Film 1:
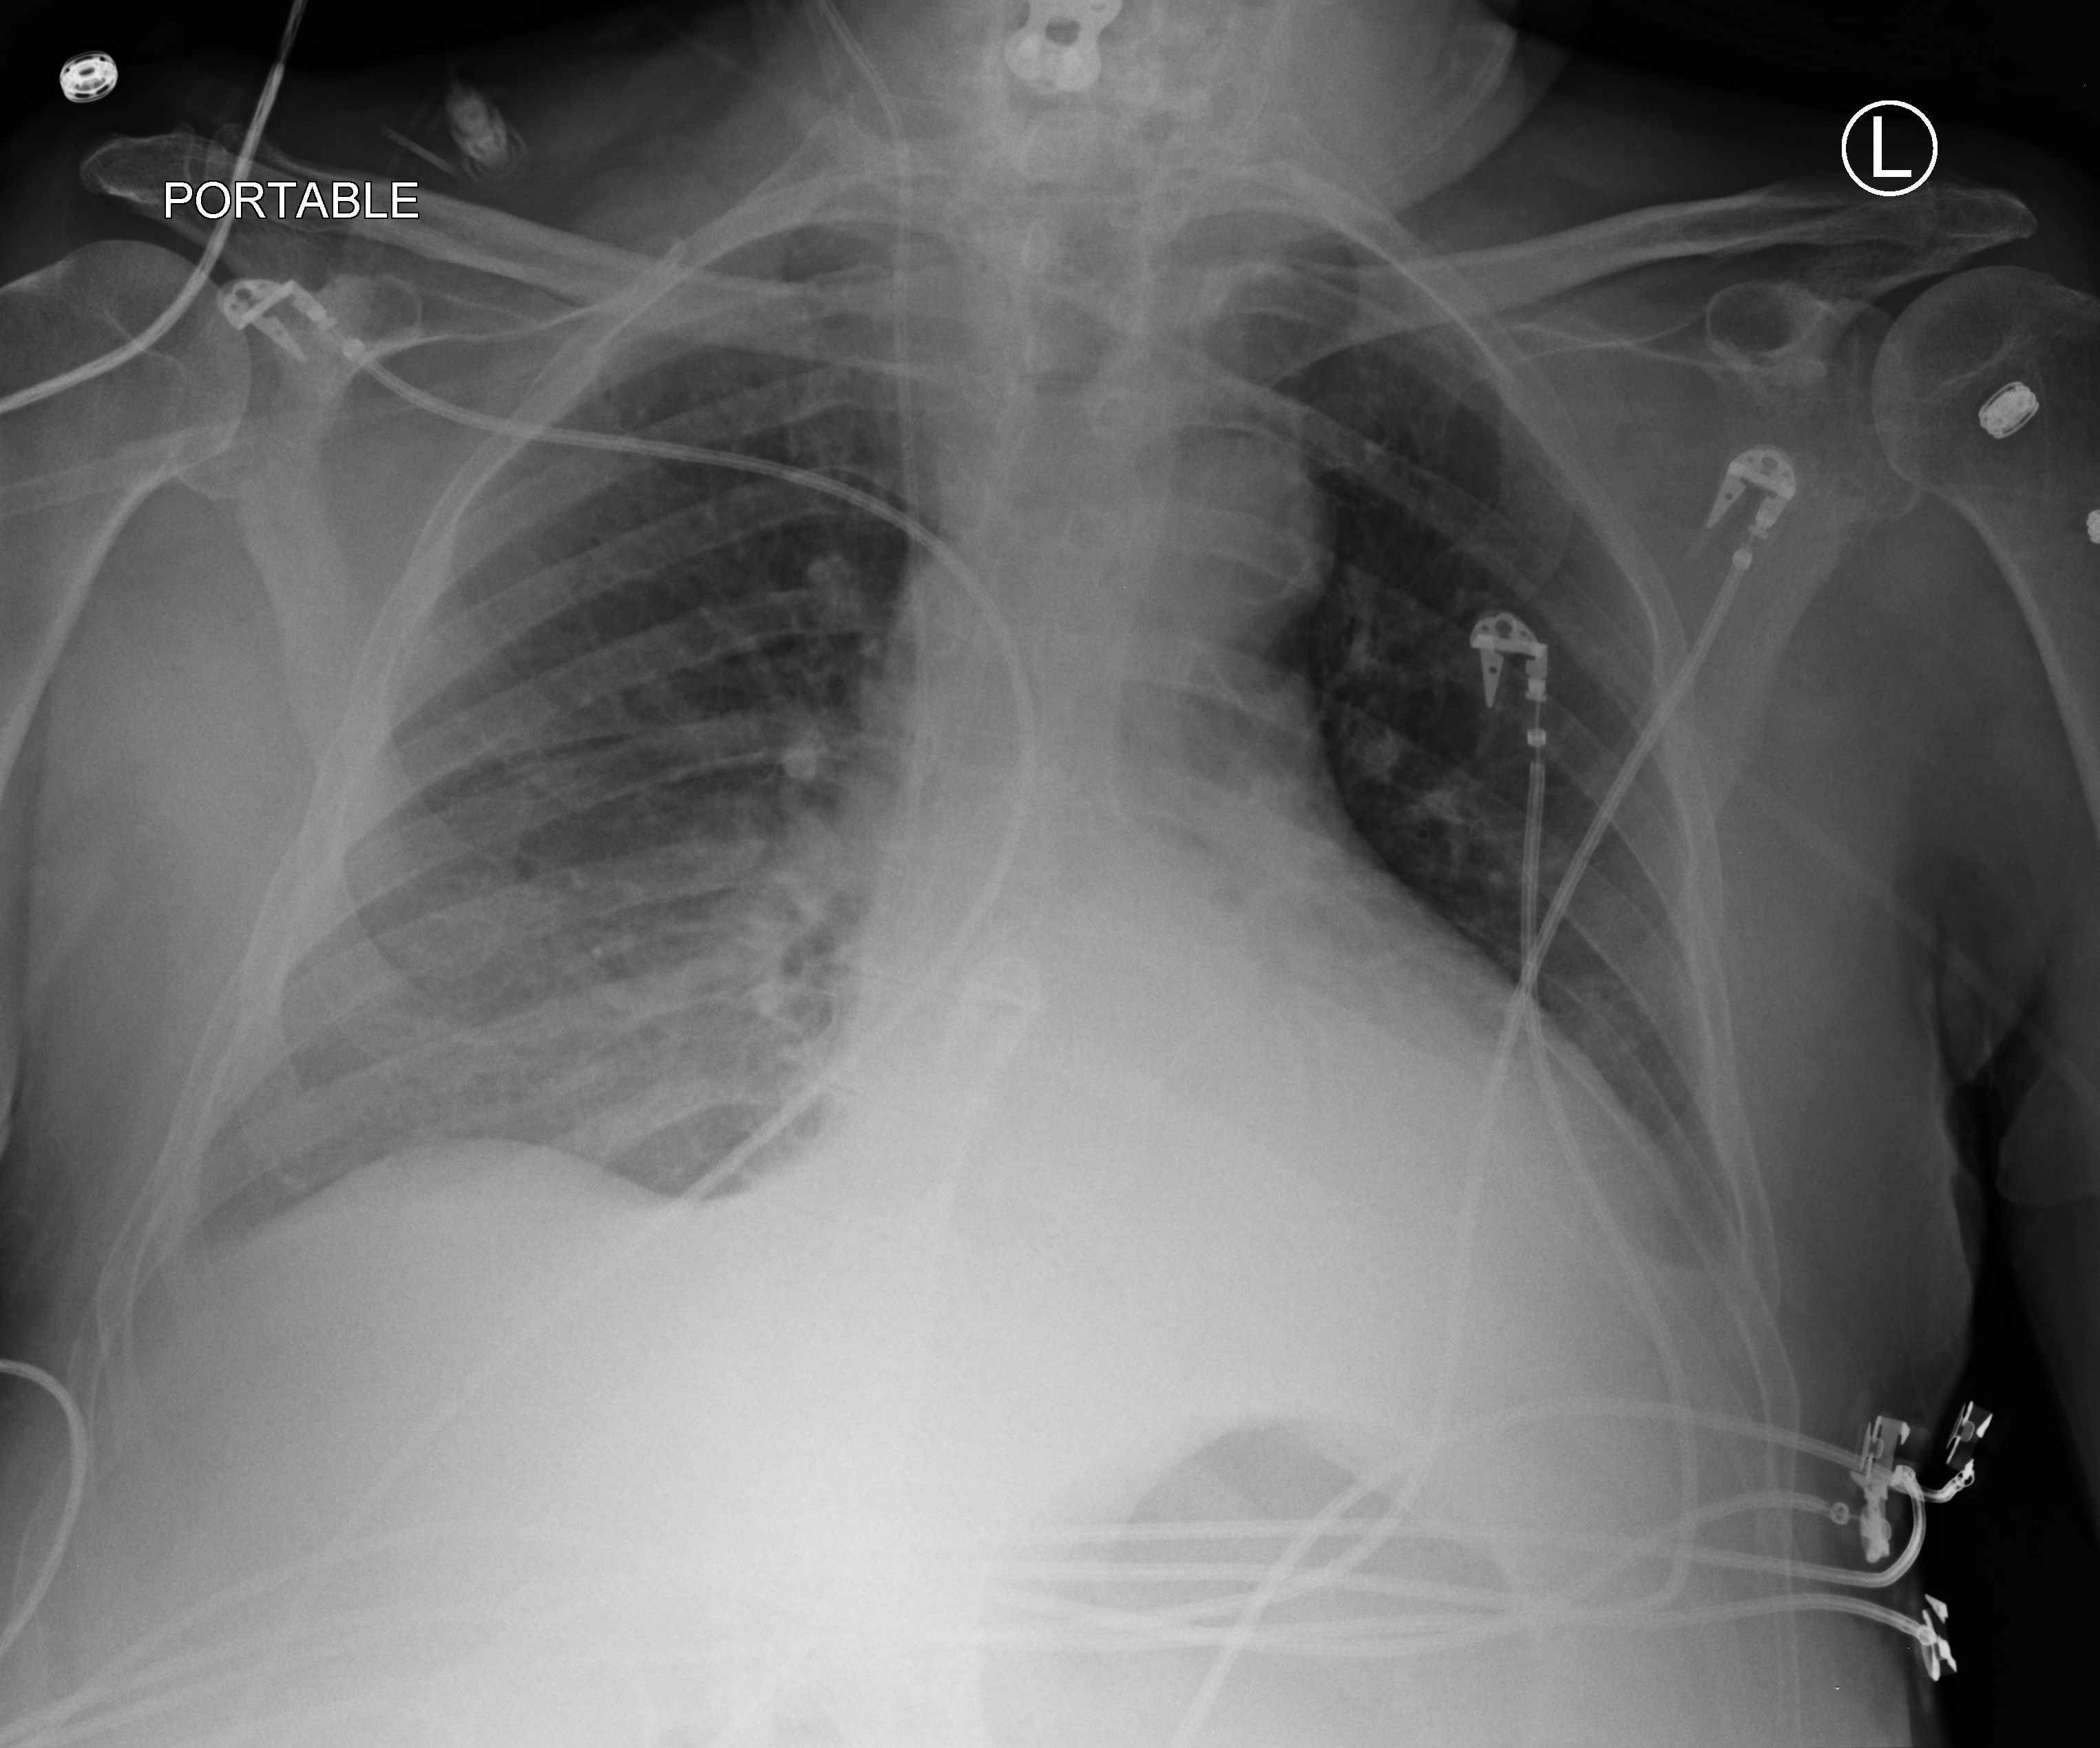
Chest X-ray, frontal view.
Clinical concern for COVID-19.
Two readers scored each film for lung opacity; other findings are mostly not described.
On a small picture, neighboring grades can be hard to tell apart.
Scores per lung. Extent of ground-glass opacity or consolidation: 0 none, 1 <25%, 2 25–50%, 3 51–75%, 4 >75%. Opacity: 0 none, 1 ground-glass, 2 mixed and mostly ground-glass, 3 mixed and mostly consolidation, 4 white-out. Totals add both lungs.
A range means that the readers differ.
Right lung extent 1–2, opacity 1–2; left lung extent 1–2, opacity 1–2. Mean totals: extent 3 of 8, opacity 3 of 8.
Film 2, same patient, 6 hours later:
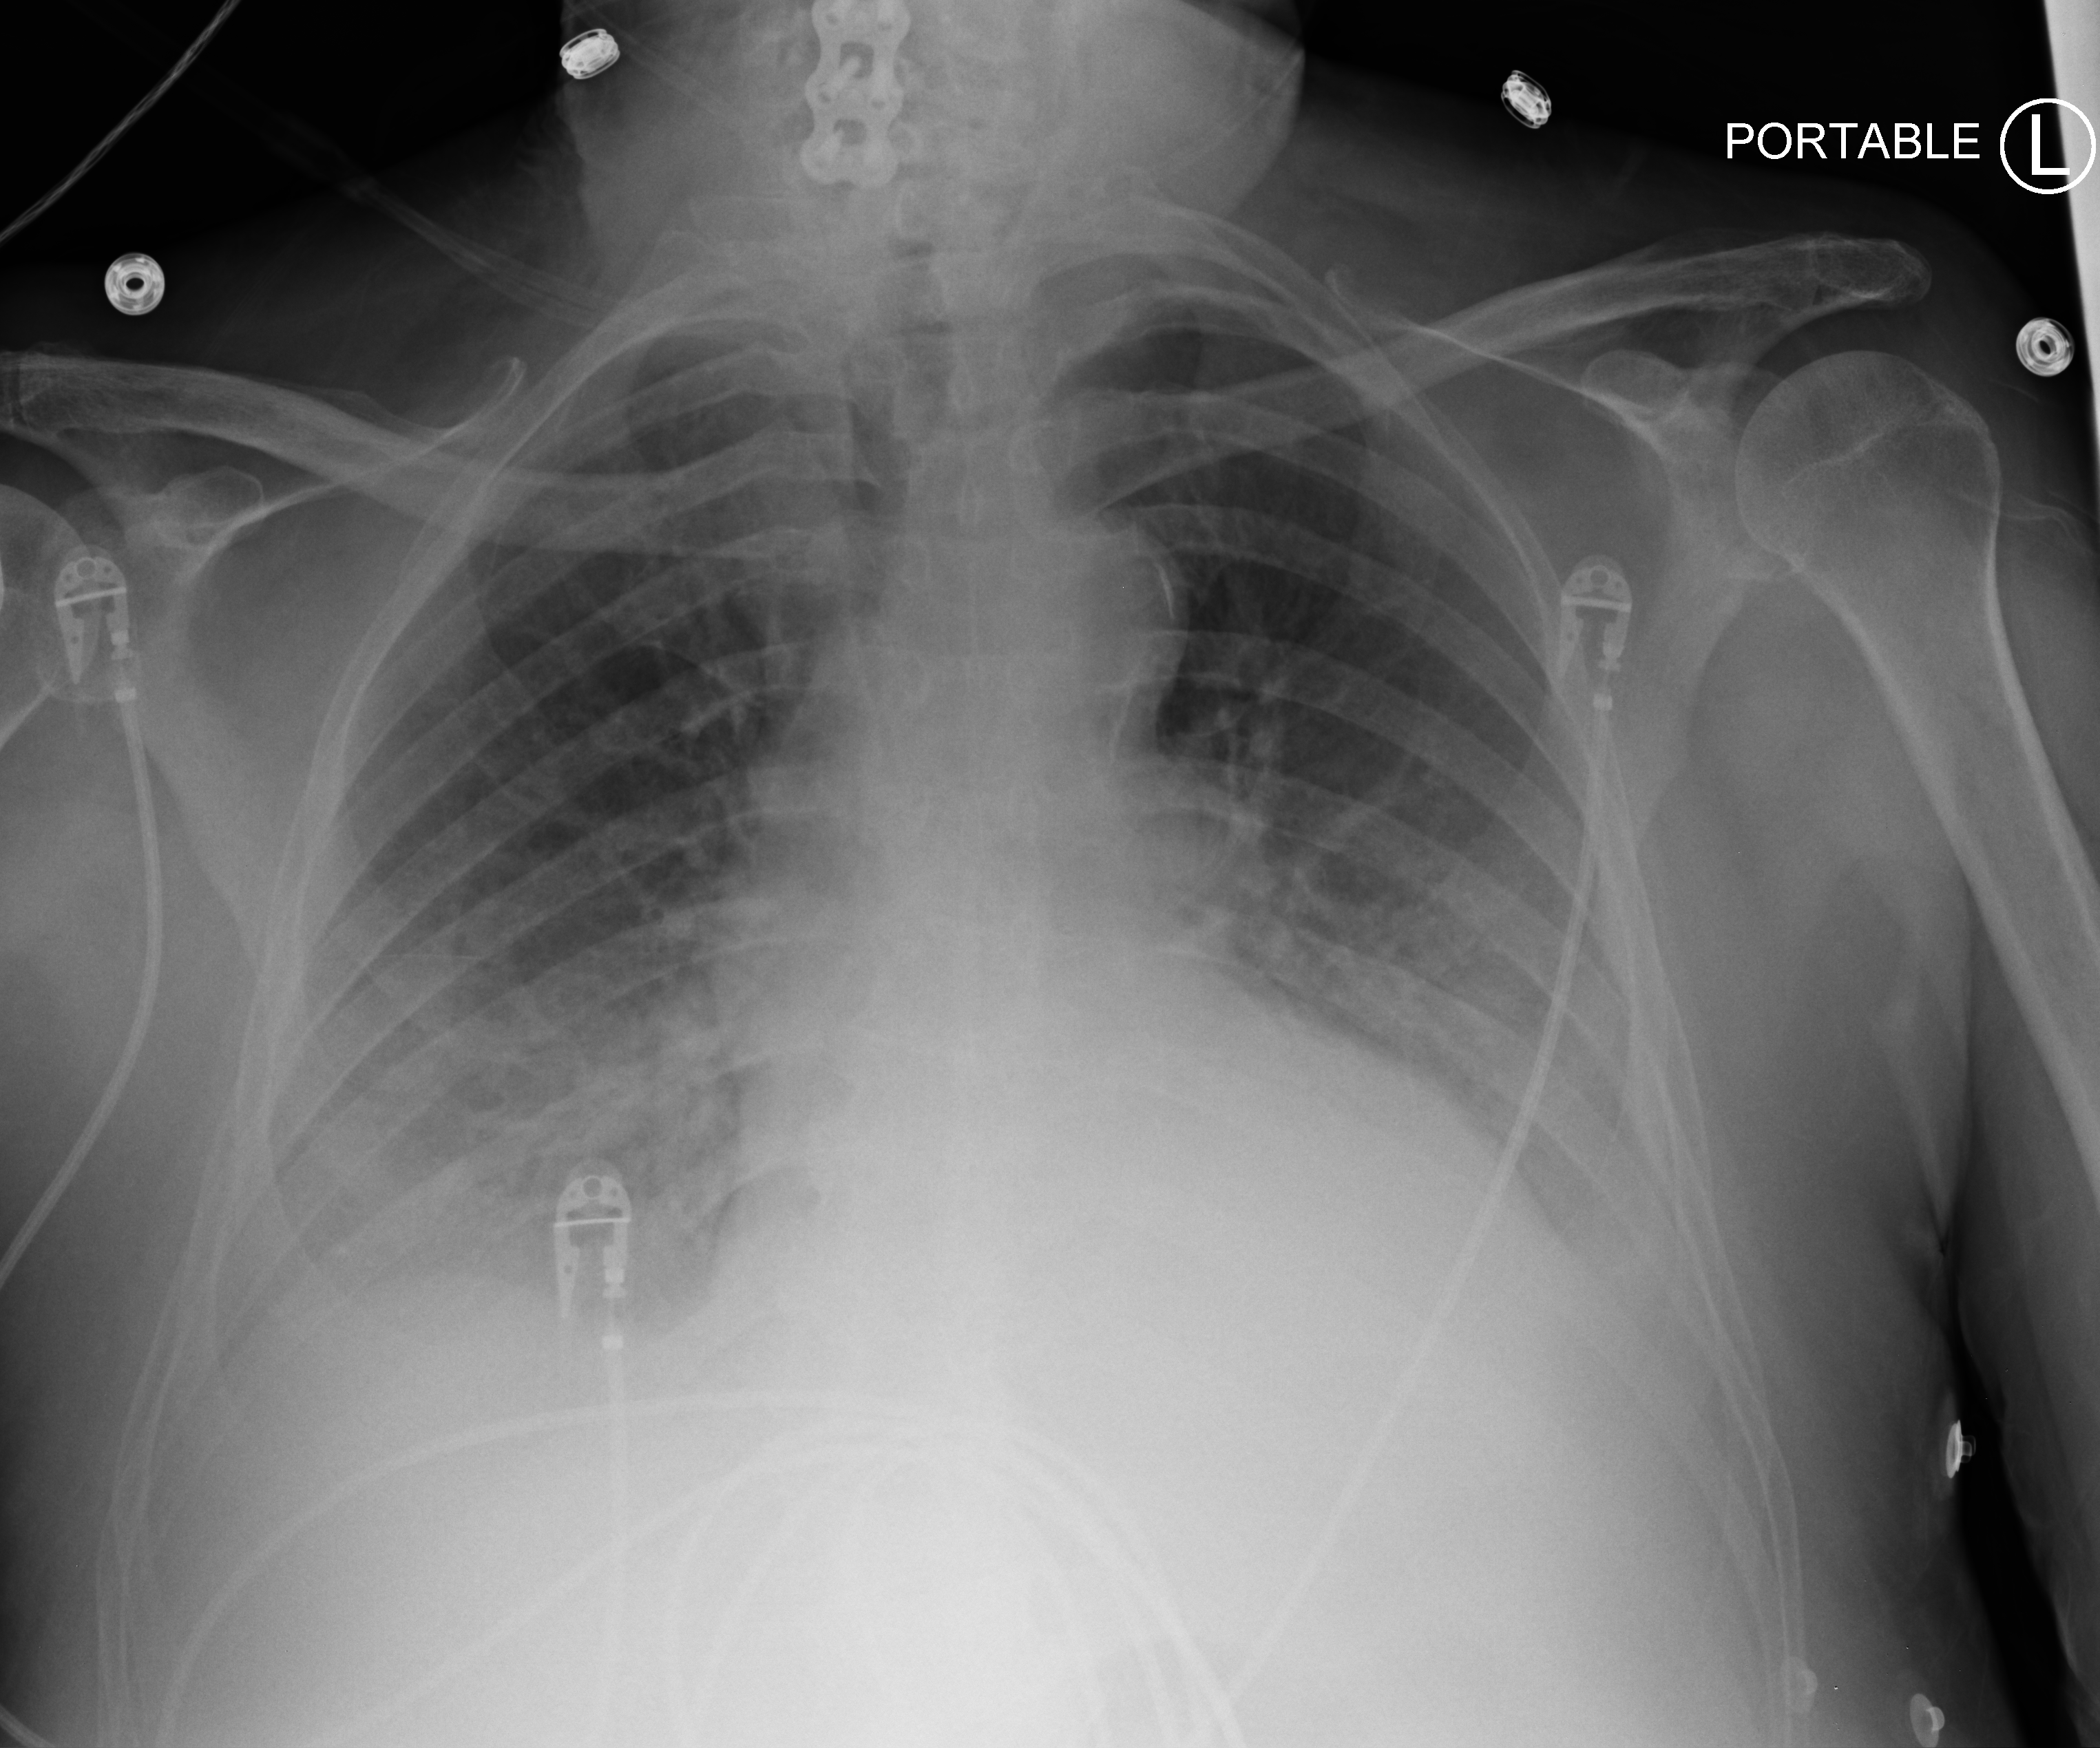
Right lung extent 2, opacity 1–2; left lung extent 2, opacity 2. Mean totals: extent 4 of 8, opacity 3.5 of 8.
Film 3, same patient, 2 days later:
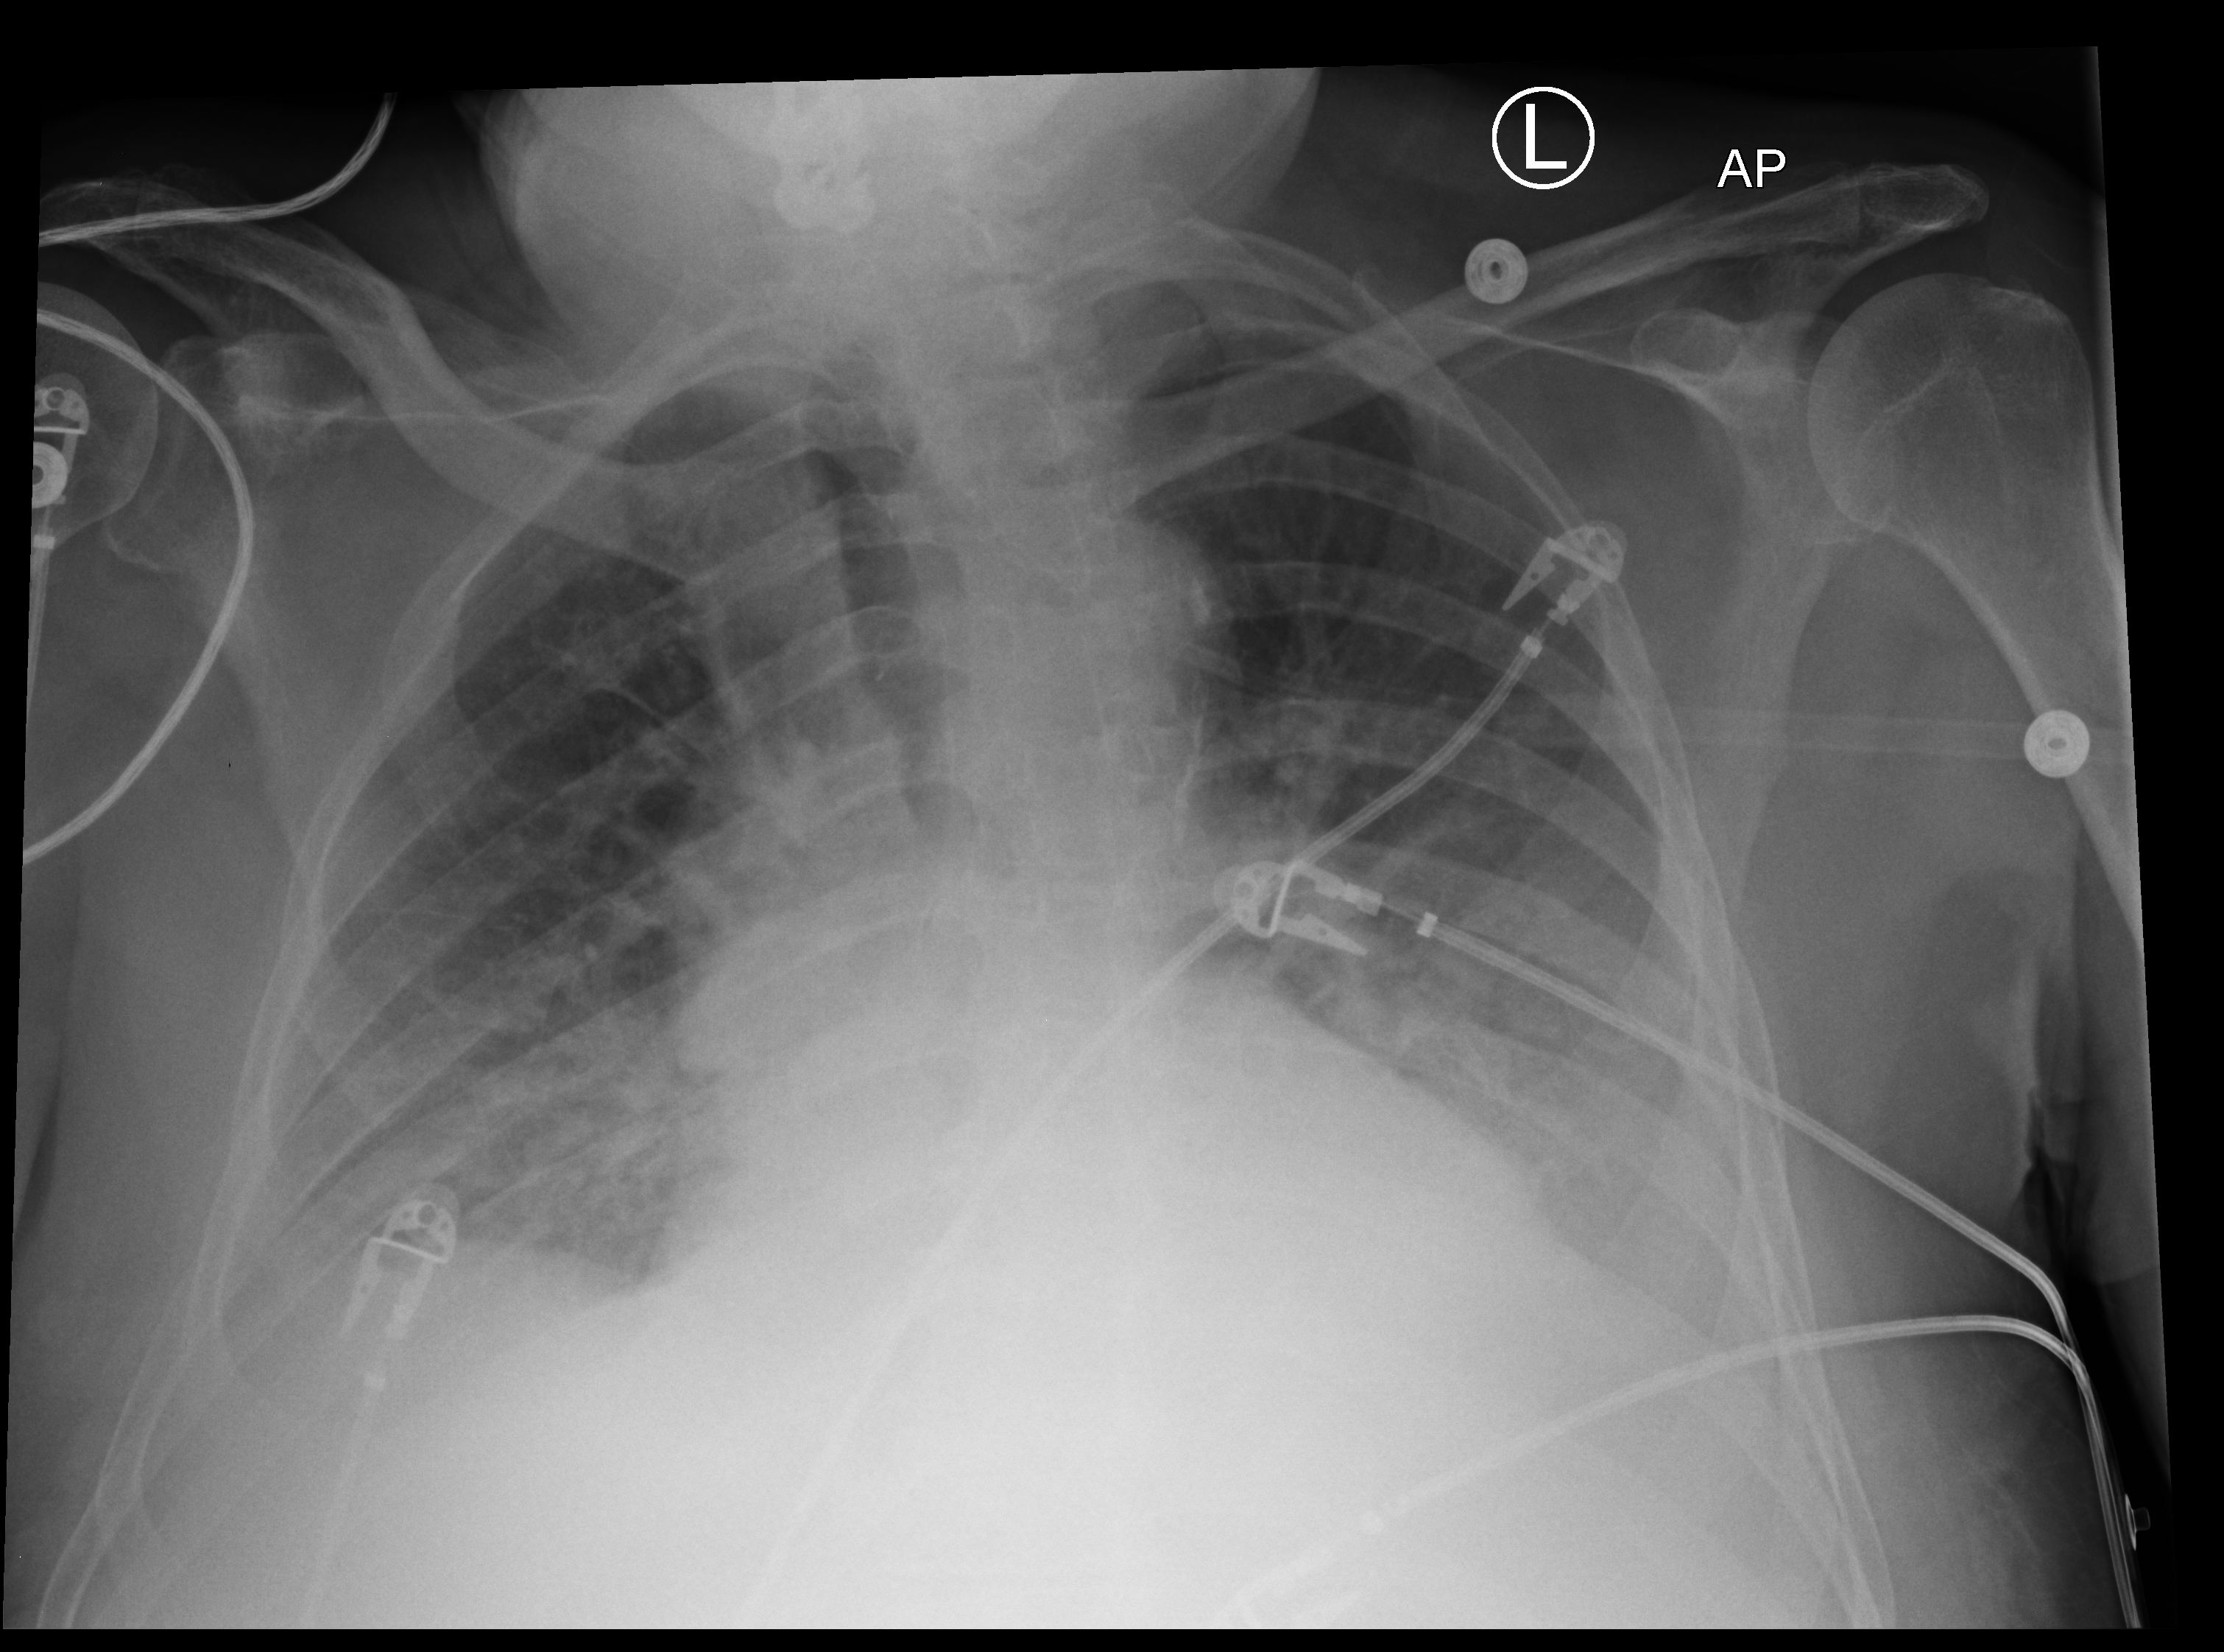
Right lung extent 2, opacity 1–2; left lung extent 2, opacity 2. Mean totals: extent 4 of 8, opacity 3.5 of 8.
Mean total extent rose from 3 of 8 on the first film to 4 on the last.